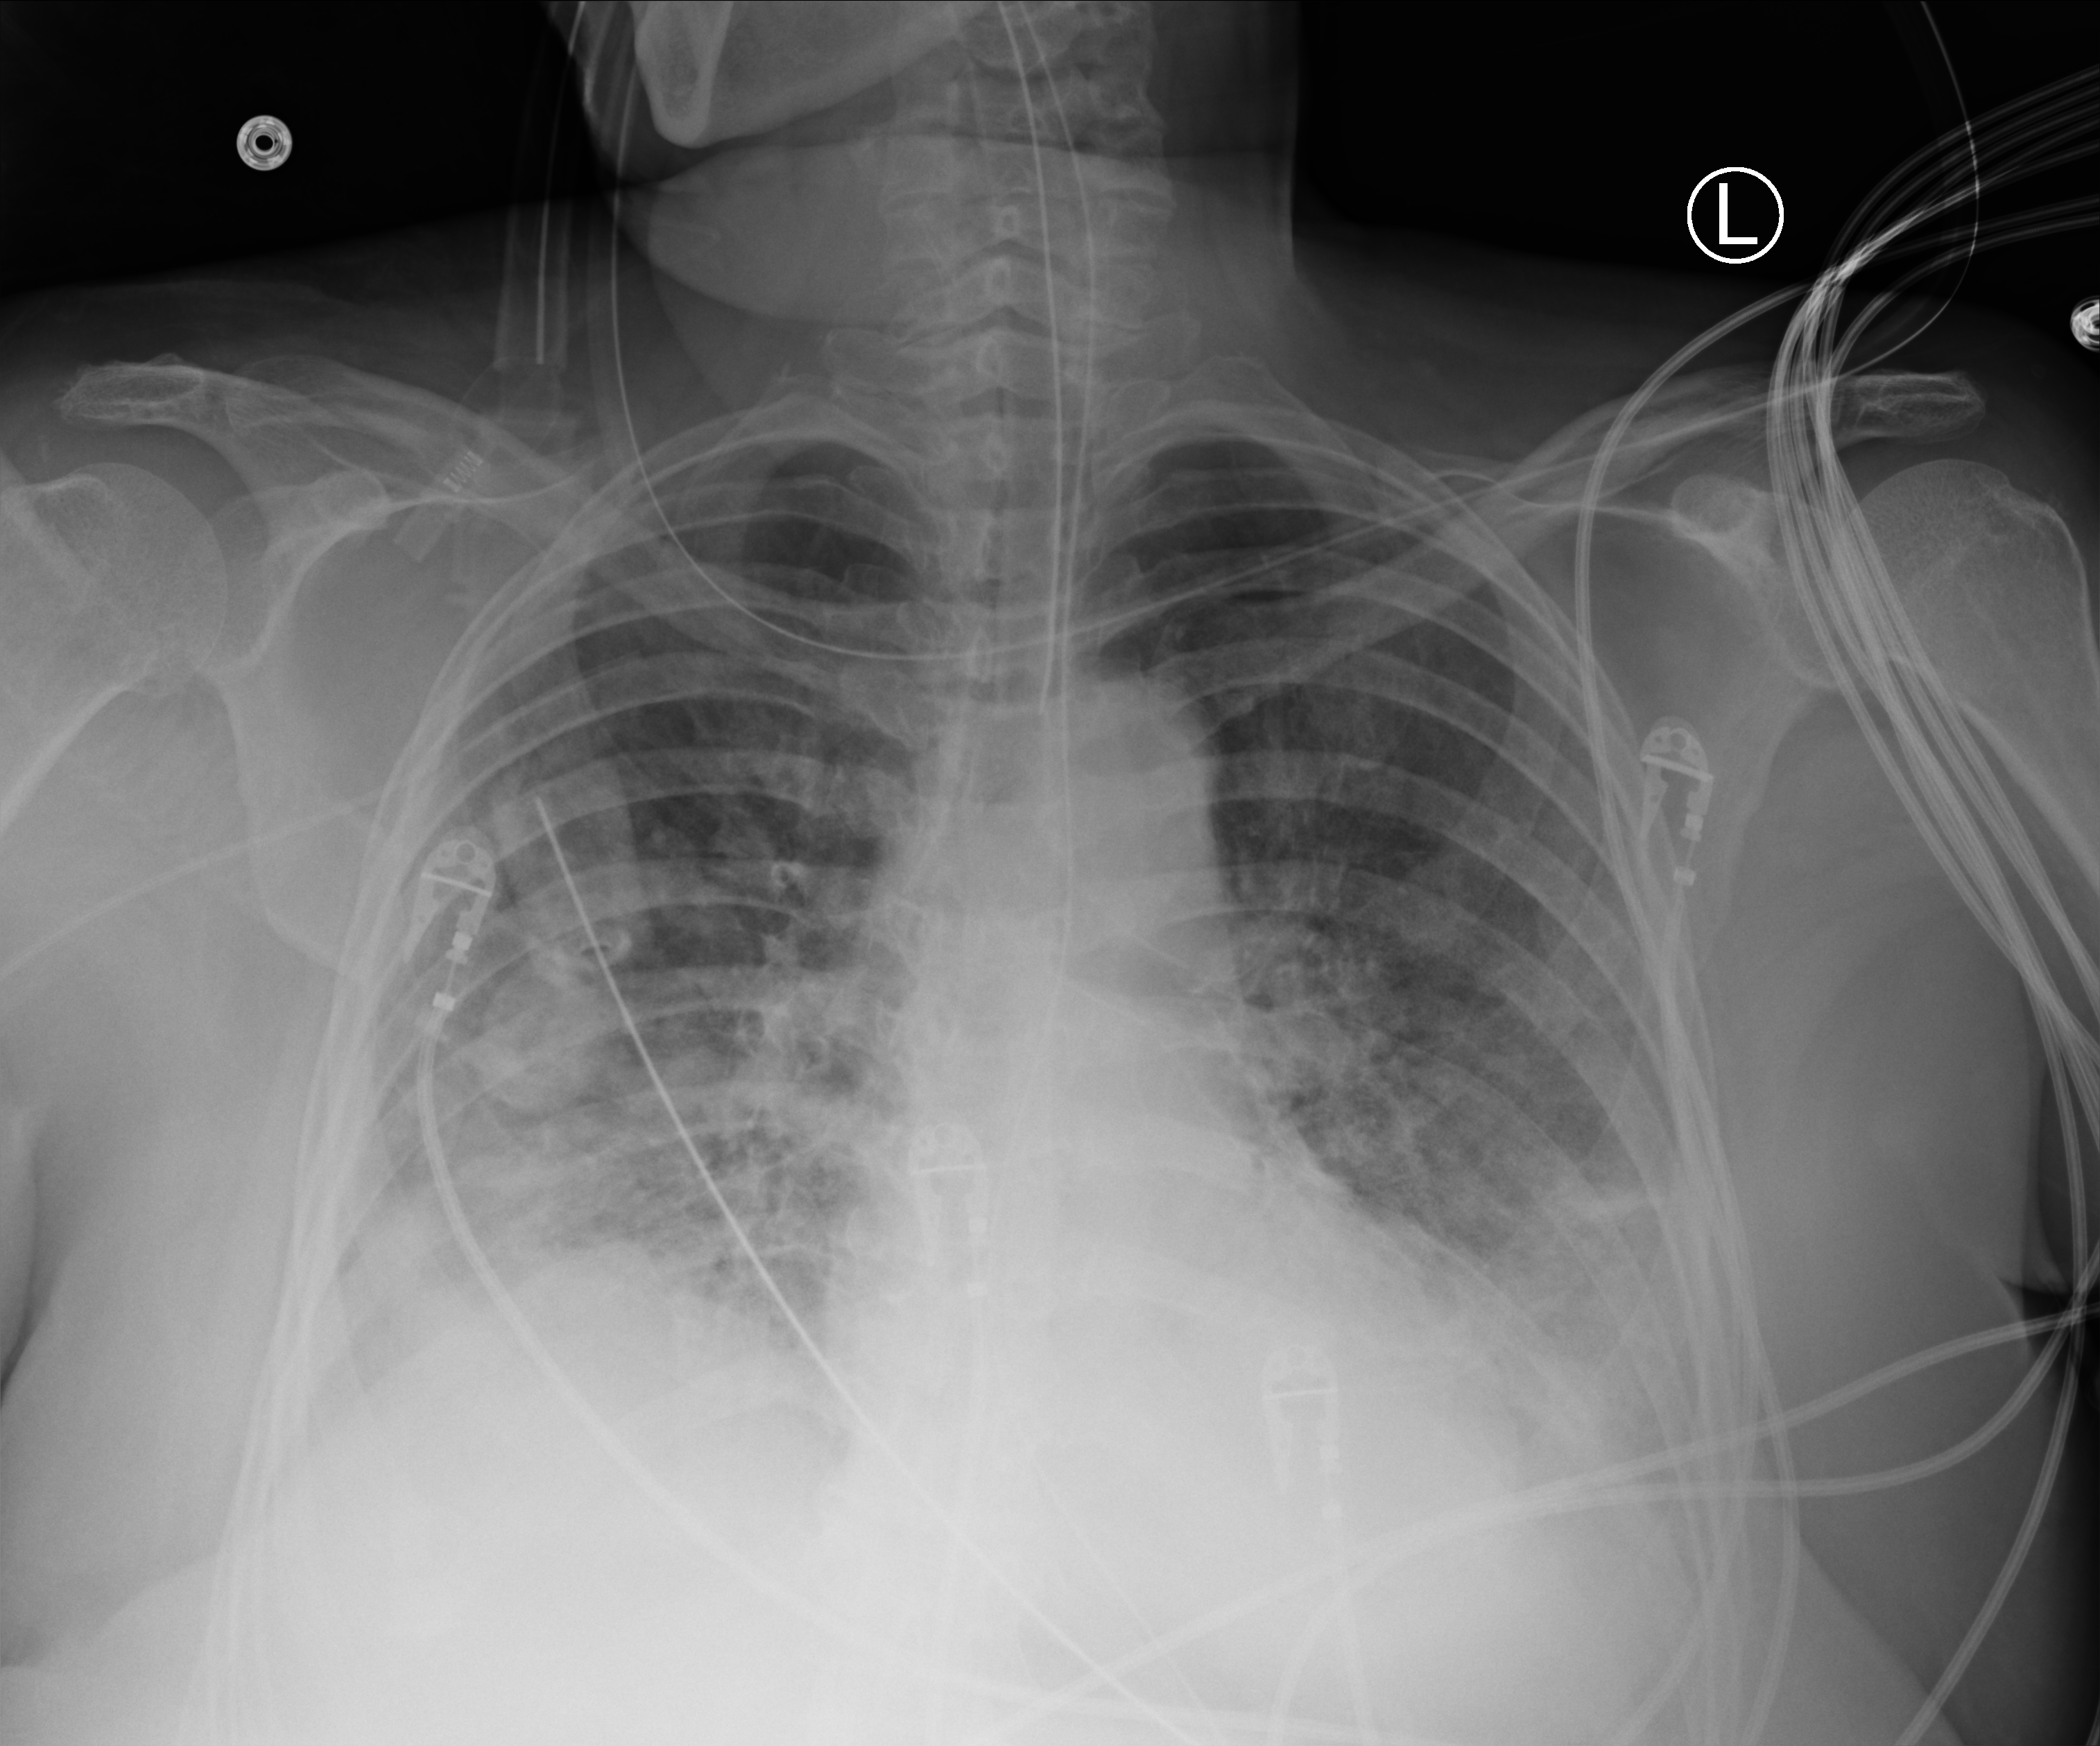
Frontal chest radiograph.
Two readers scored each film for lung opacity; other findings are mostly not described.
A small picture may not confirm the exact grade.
Right lung: one reader saw mixed opacity, mostly consolidation, involving 51–75%; the other saw mixed opacity, mostly ground-glass, involving 51–75%. Left lung: one reader saw mixed opacity, mostly consolidation, involving 51–75%; the other saw mixed opacity, mostly ground-glass, involving 51–75%.